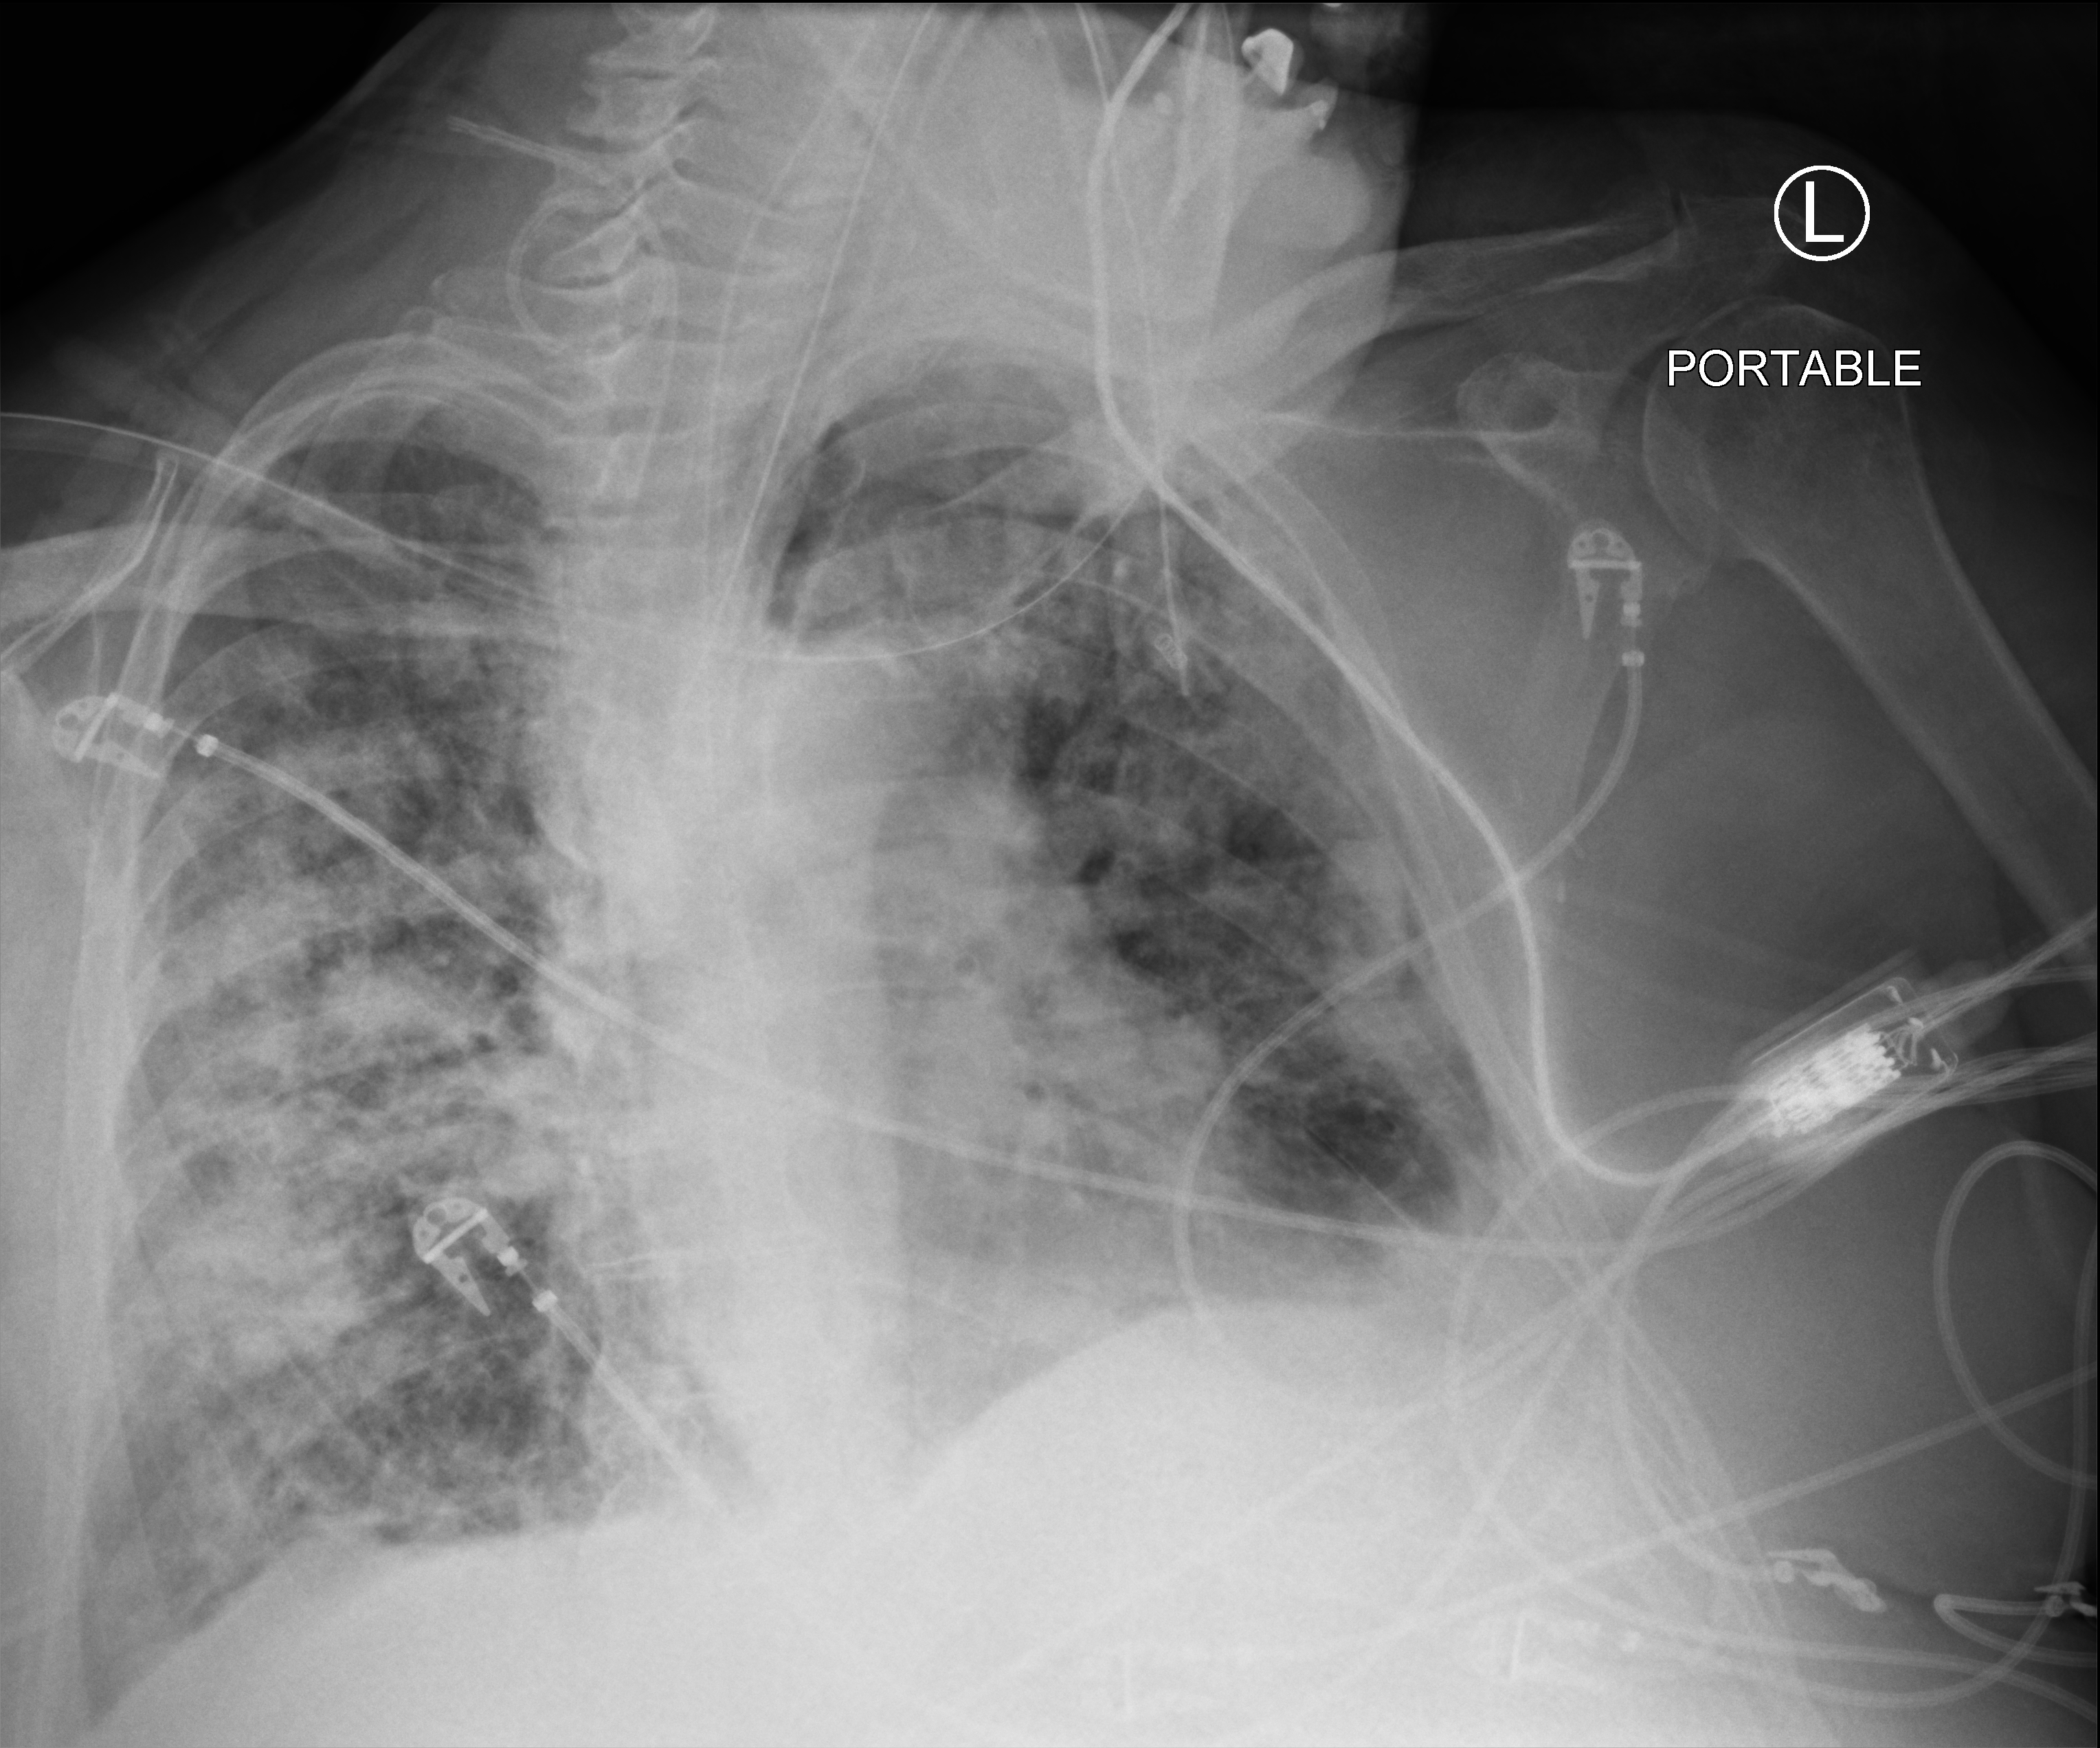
Frontal chest radiograph.
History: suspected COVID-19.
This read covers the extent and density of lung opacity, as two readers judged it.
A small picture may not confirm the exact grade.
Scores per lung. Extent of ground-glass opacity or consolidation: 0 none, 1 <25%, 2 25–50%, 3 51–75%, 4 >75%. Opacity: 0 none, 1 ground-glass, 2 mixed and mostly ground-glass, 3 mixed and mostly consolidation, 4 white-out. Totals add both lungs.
Reader 1: extent right 4, left 4 (total 8); opacity right 3, left 2 (total 5).
Reader 2: extent right 4, left 4 (total 8); opacity right 3, left 2 (total 5).